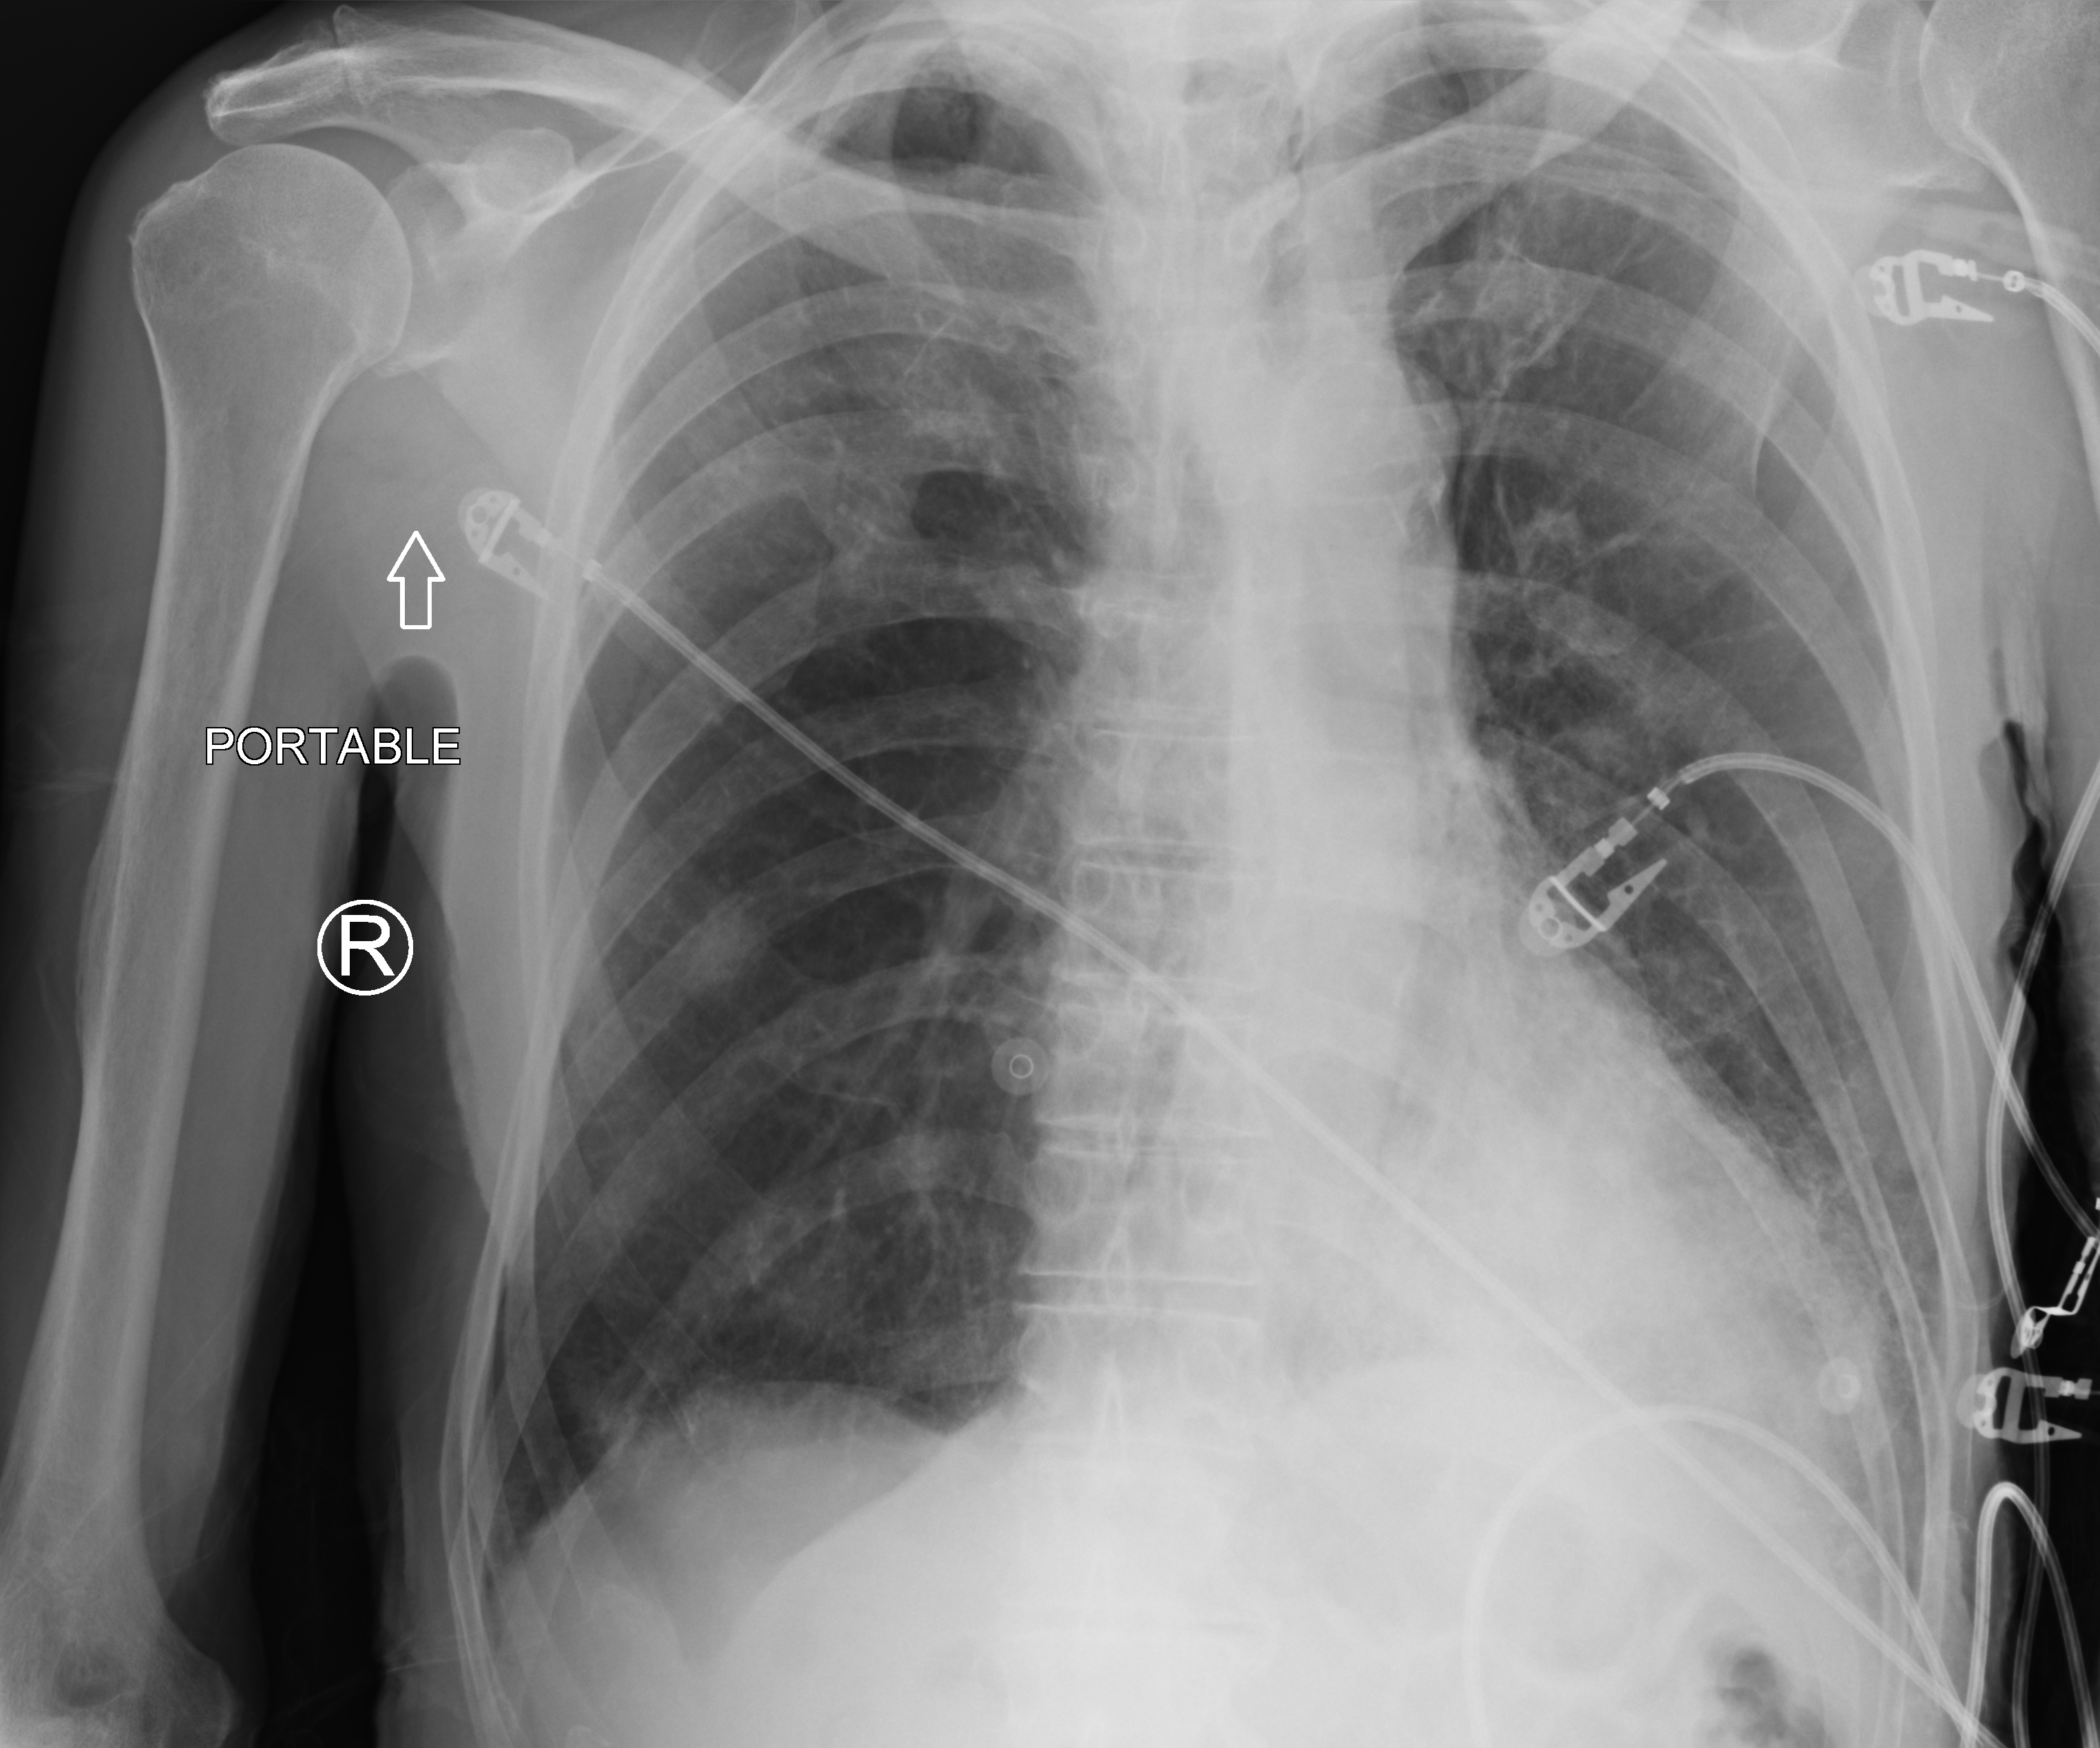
Frontal chest film.
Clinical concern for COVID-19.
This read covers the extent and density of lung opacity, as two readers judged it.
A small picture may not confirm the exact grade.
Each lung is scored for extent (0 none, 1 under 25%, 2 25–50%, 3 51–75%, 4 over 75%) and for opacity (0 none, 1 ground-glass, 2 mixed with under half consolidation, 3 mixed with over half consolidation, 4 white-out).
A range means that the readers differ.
Right lung extent 1, opacity 1; left lung extent 1–2, opacity 2–3. Mean totals: extent 2.5 of 8, opacity 3.5 of 8.